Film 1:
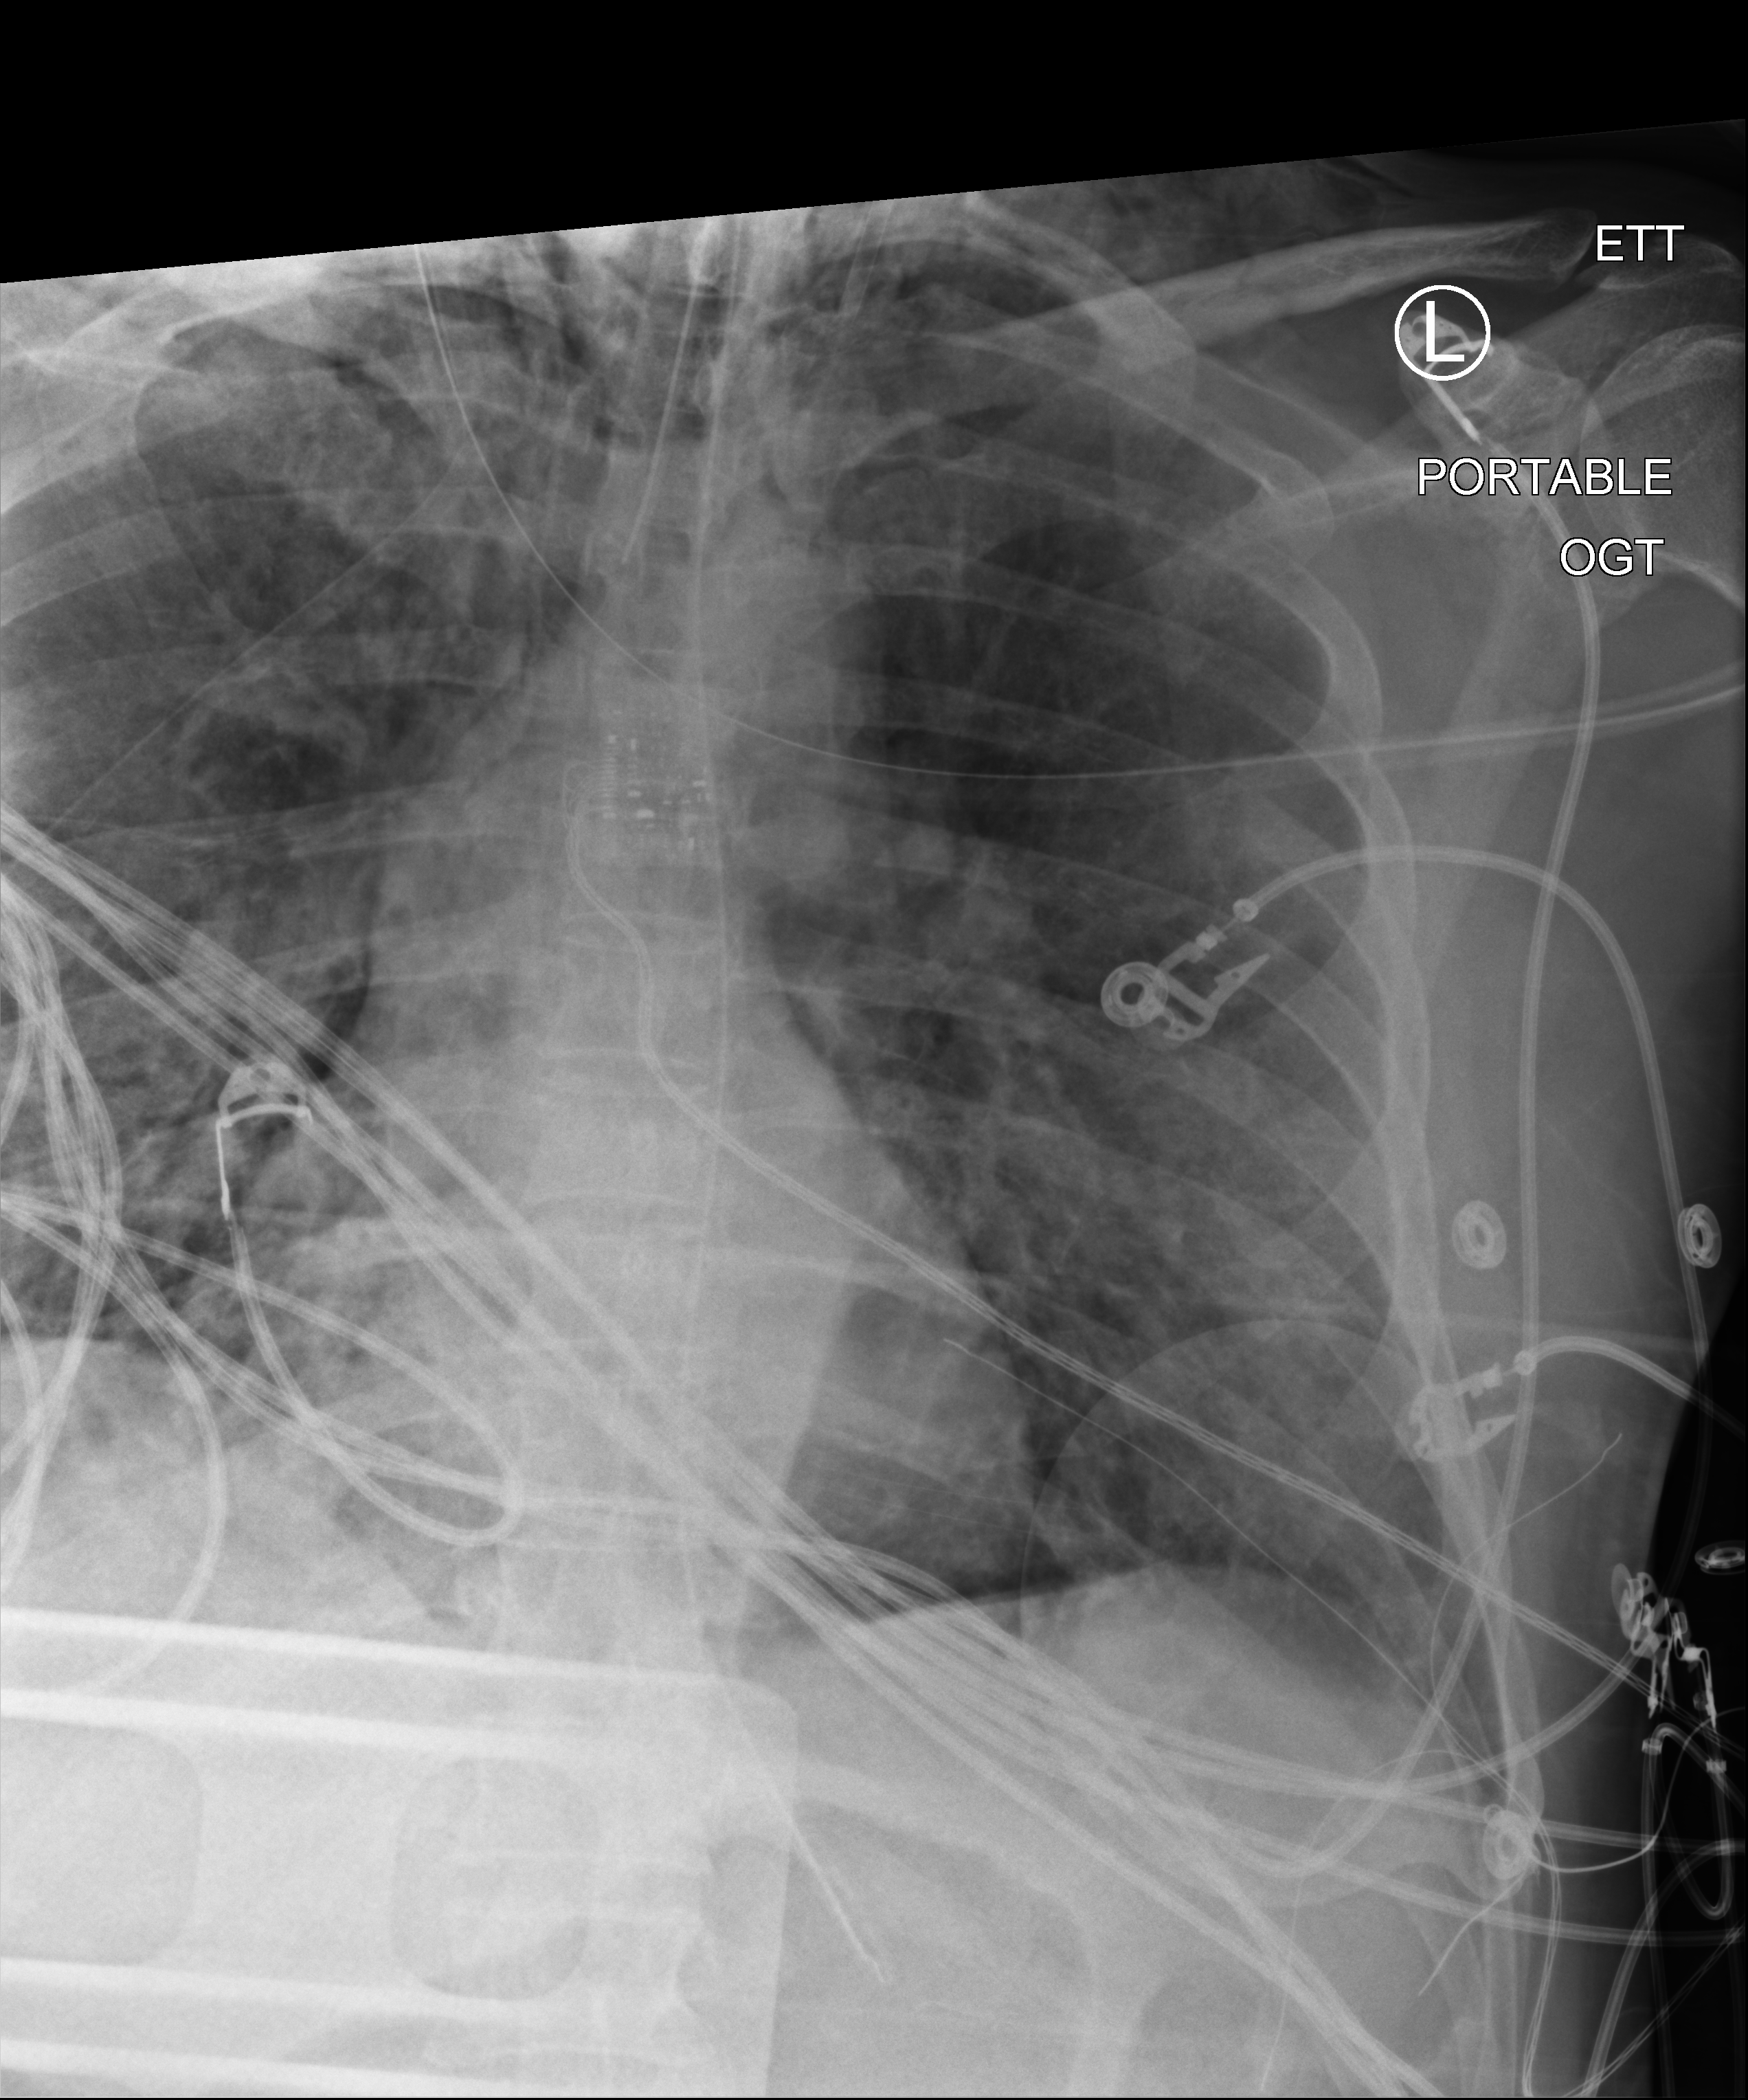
Frontal chest film.
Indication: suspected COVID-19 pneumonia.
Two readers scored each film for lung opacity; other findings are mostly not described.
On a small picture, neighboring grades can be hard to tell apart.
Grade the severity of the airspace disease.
Right lung: mixed opacity, mostly ground-glass, involving over 75%. Left lung: ground-glass opacity, involving 25–75% (readers differ).
Note: nasogastric tube present.
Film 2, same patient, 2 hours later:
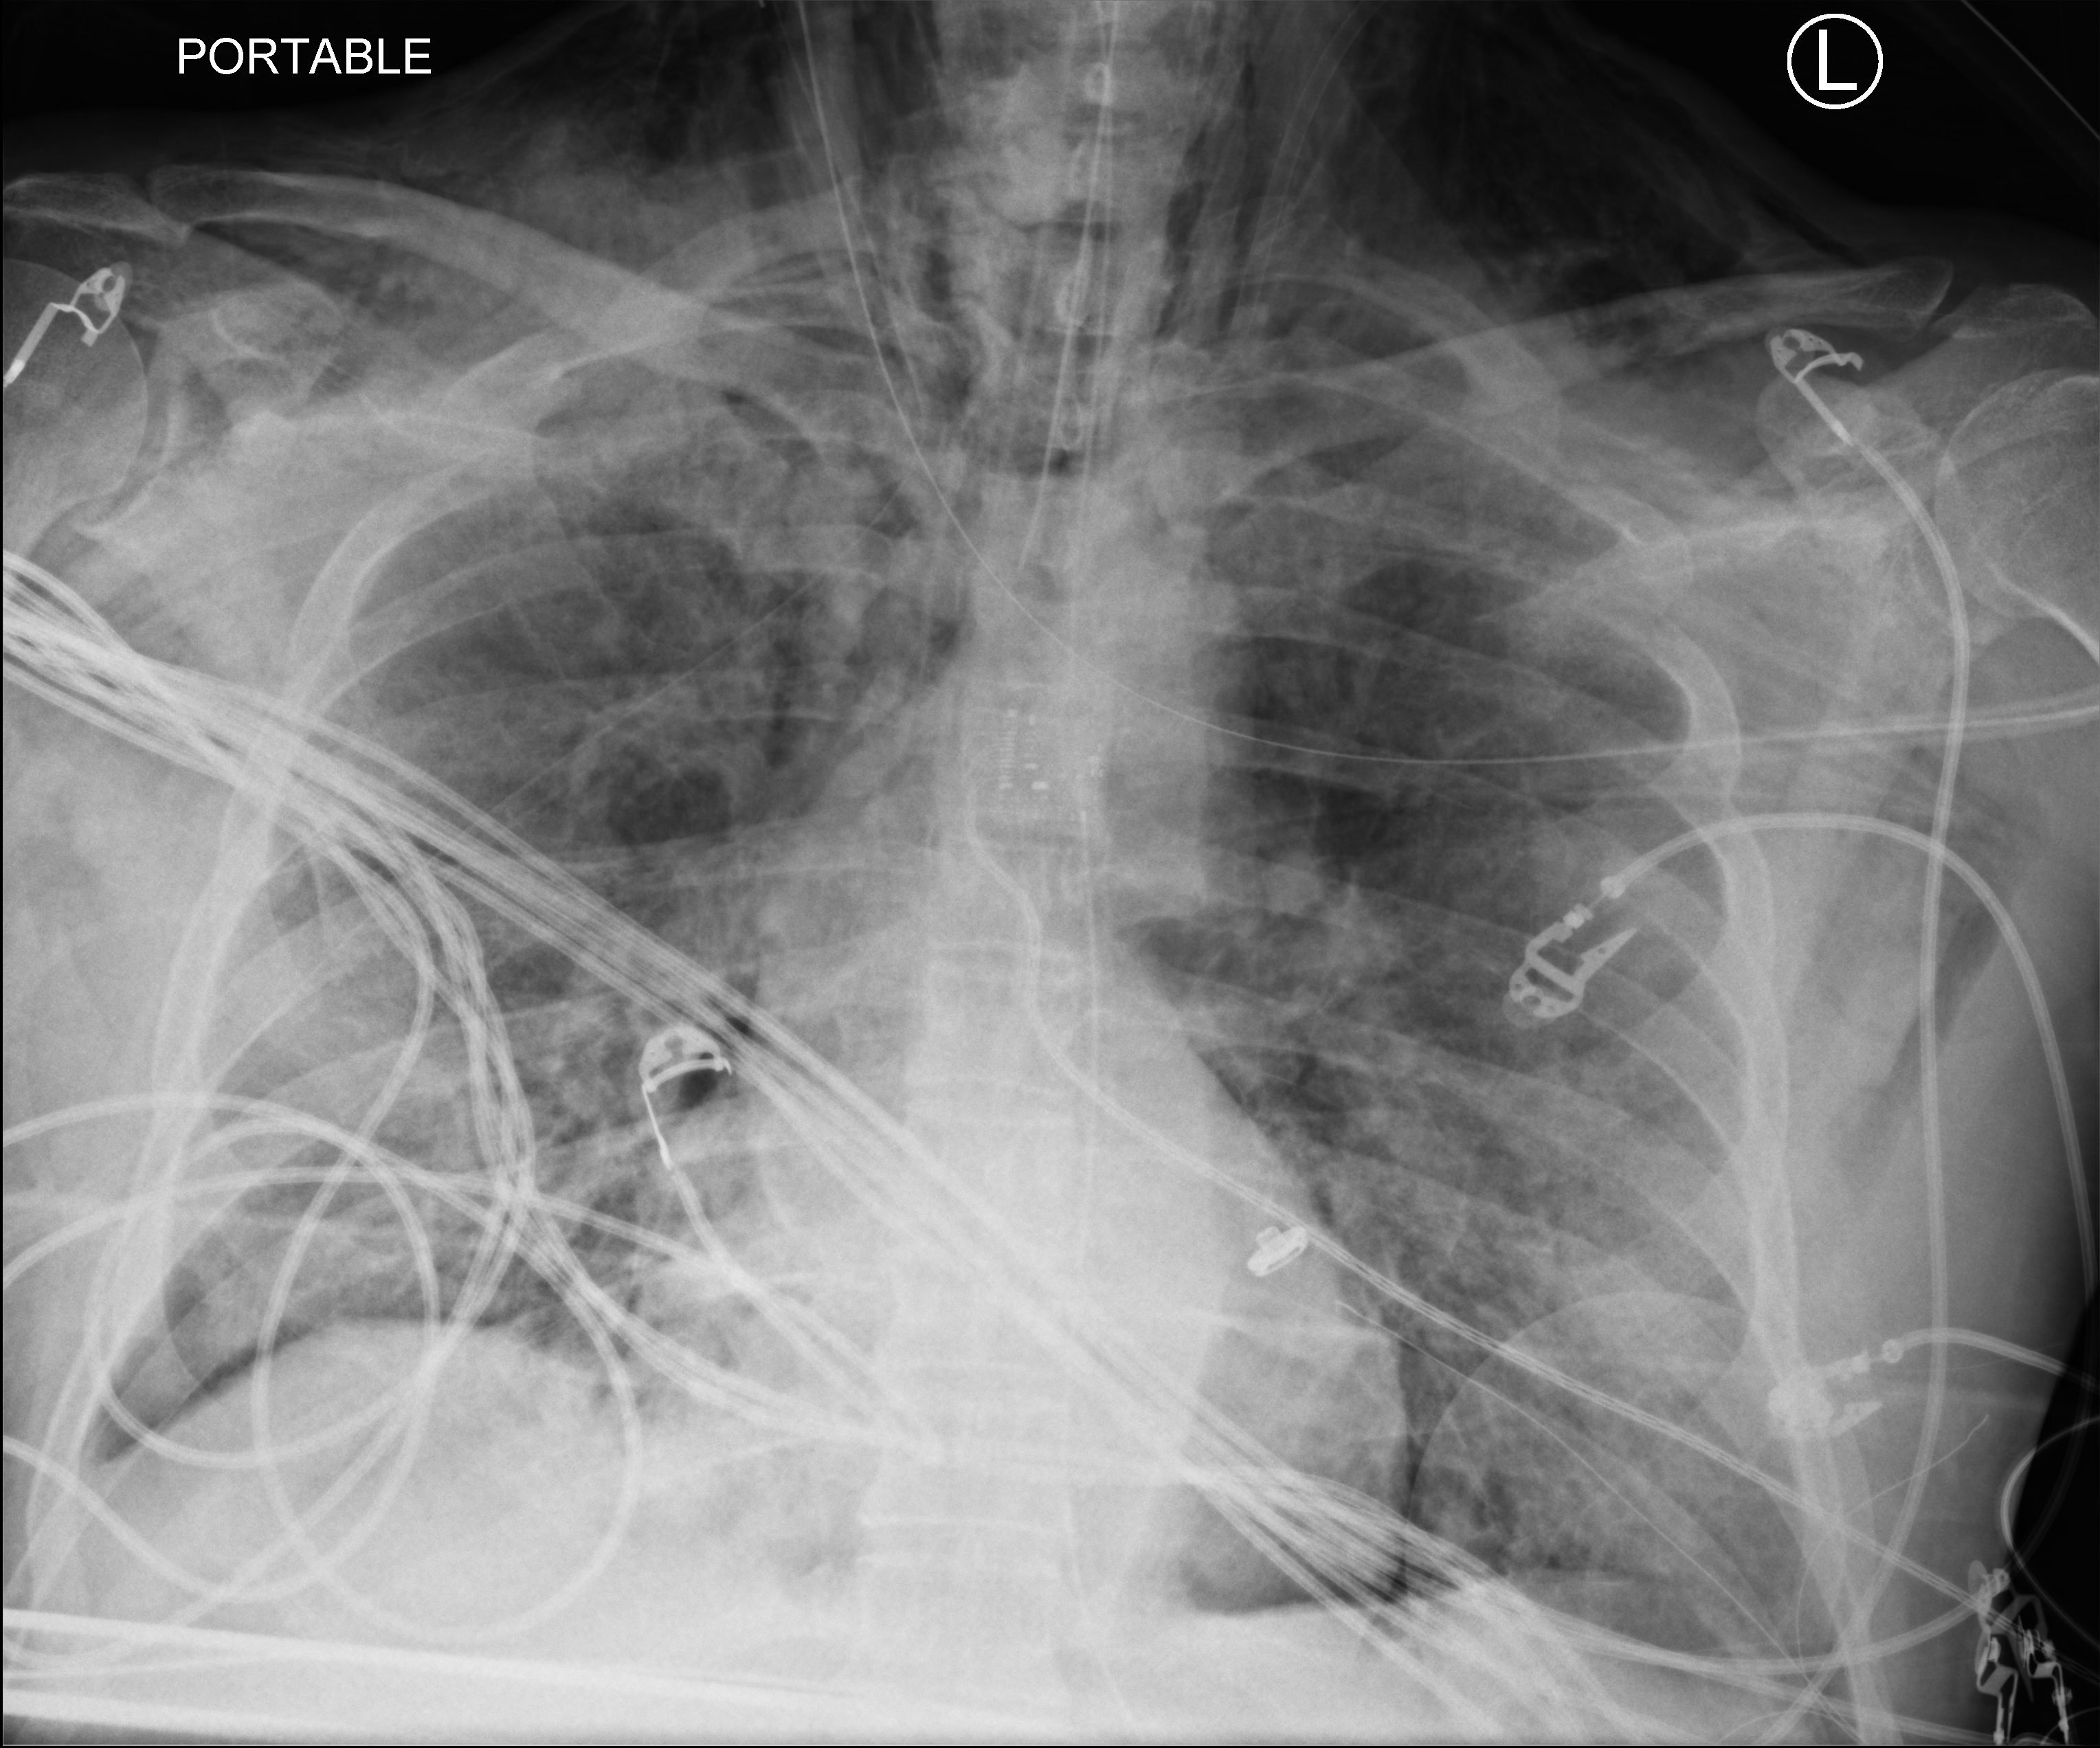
Right lung: mixed opacity, mostly ground-glass, involving over 75%. Left lung: mixed opacity, mostly ground-glass, involving over 75%.
From the first film to the last, mean total extent rose from 6.5 to 8 of 8.